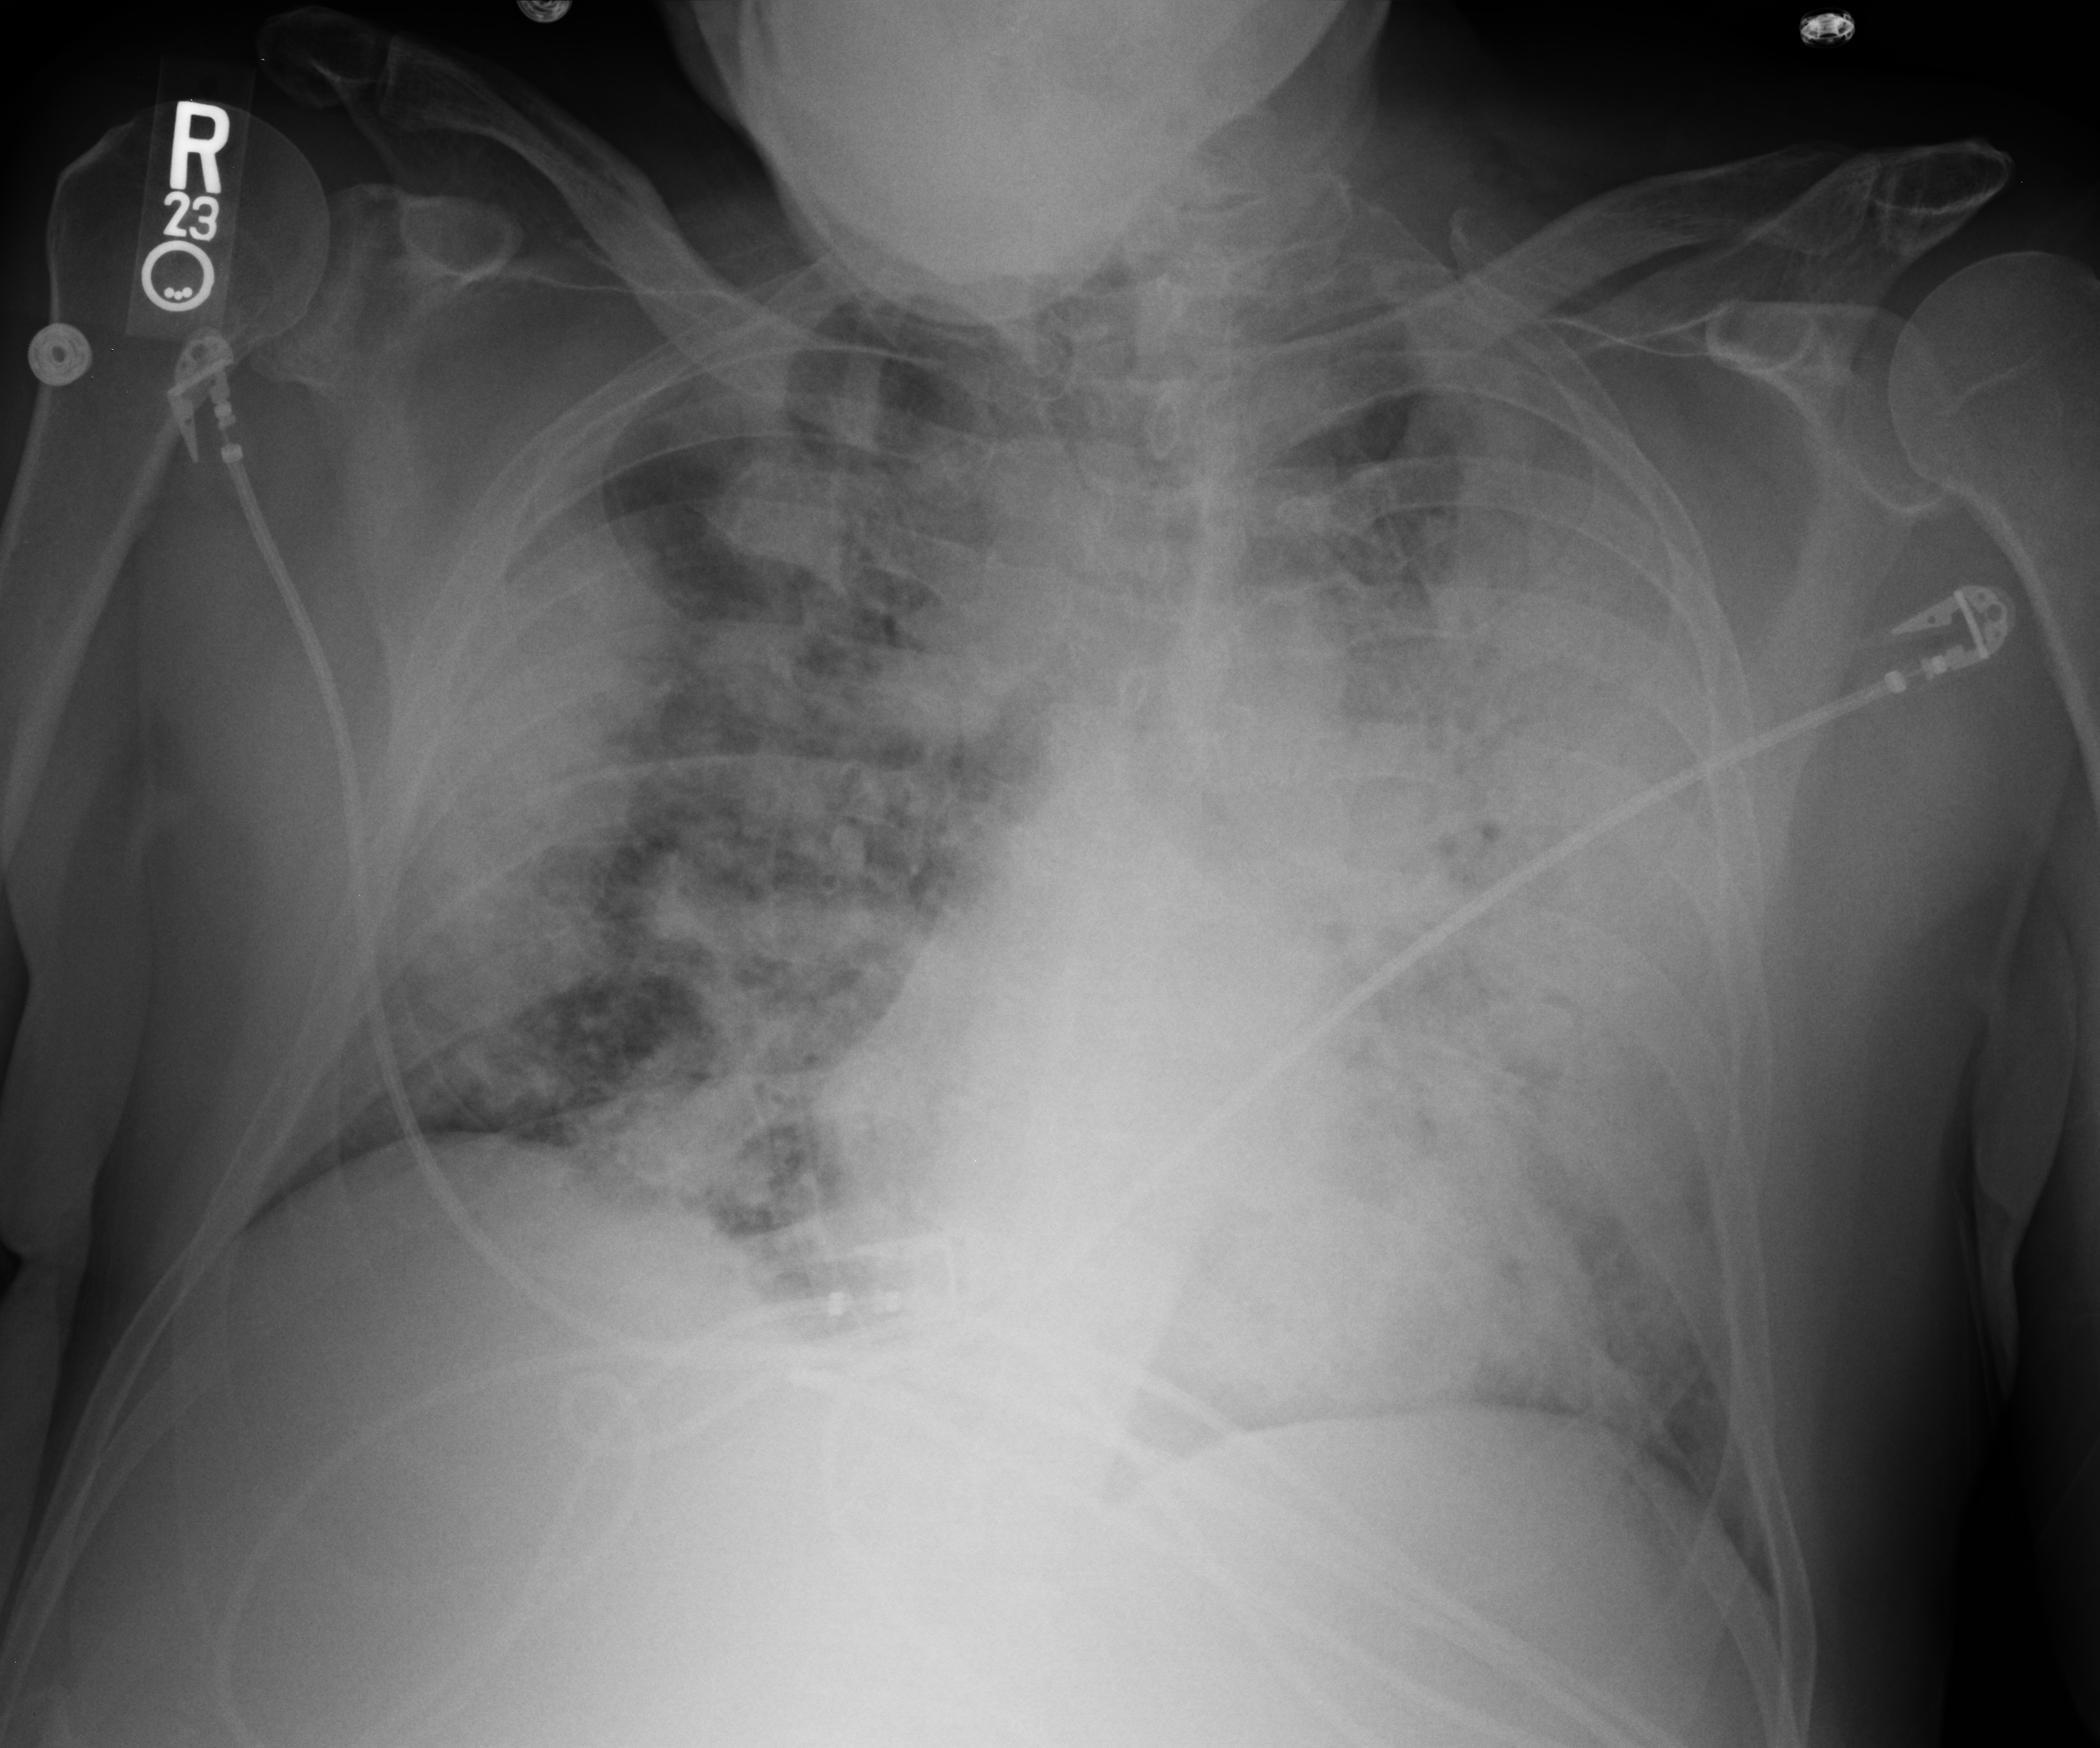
Chest X-ray, frontal view.
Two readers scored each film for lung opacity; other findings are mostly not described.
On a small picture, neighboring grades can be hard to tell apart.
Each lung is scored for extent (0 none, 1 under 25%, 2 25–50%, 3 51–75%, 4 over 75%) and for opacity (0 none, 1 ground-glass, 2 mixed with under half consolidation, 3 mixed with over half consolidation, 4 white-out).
{"reads": [{"right_extent": 4, "right_opacity": 4, "left_extent": 4, "left_opacity": 4}, {"right_extent": 4, "right_opacity": 3, "left_extent": 4, "left_opacity": 4}]}